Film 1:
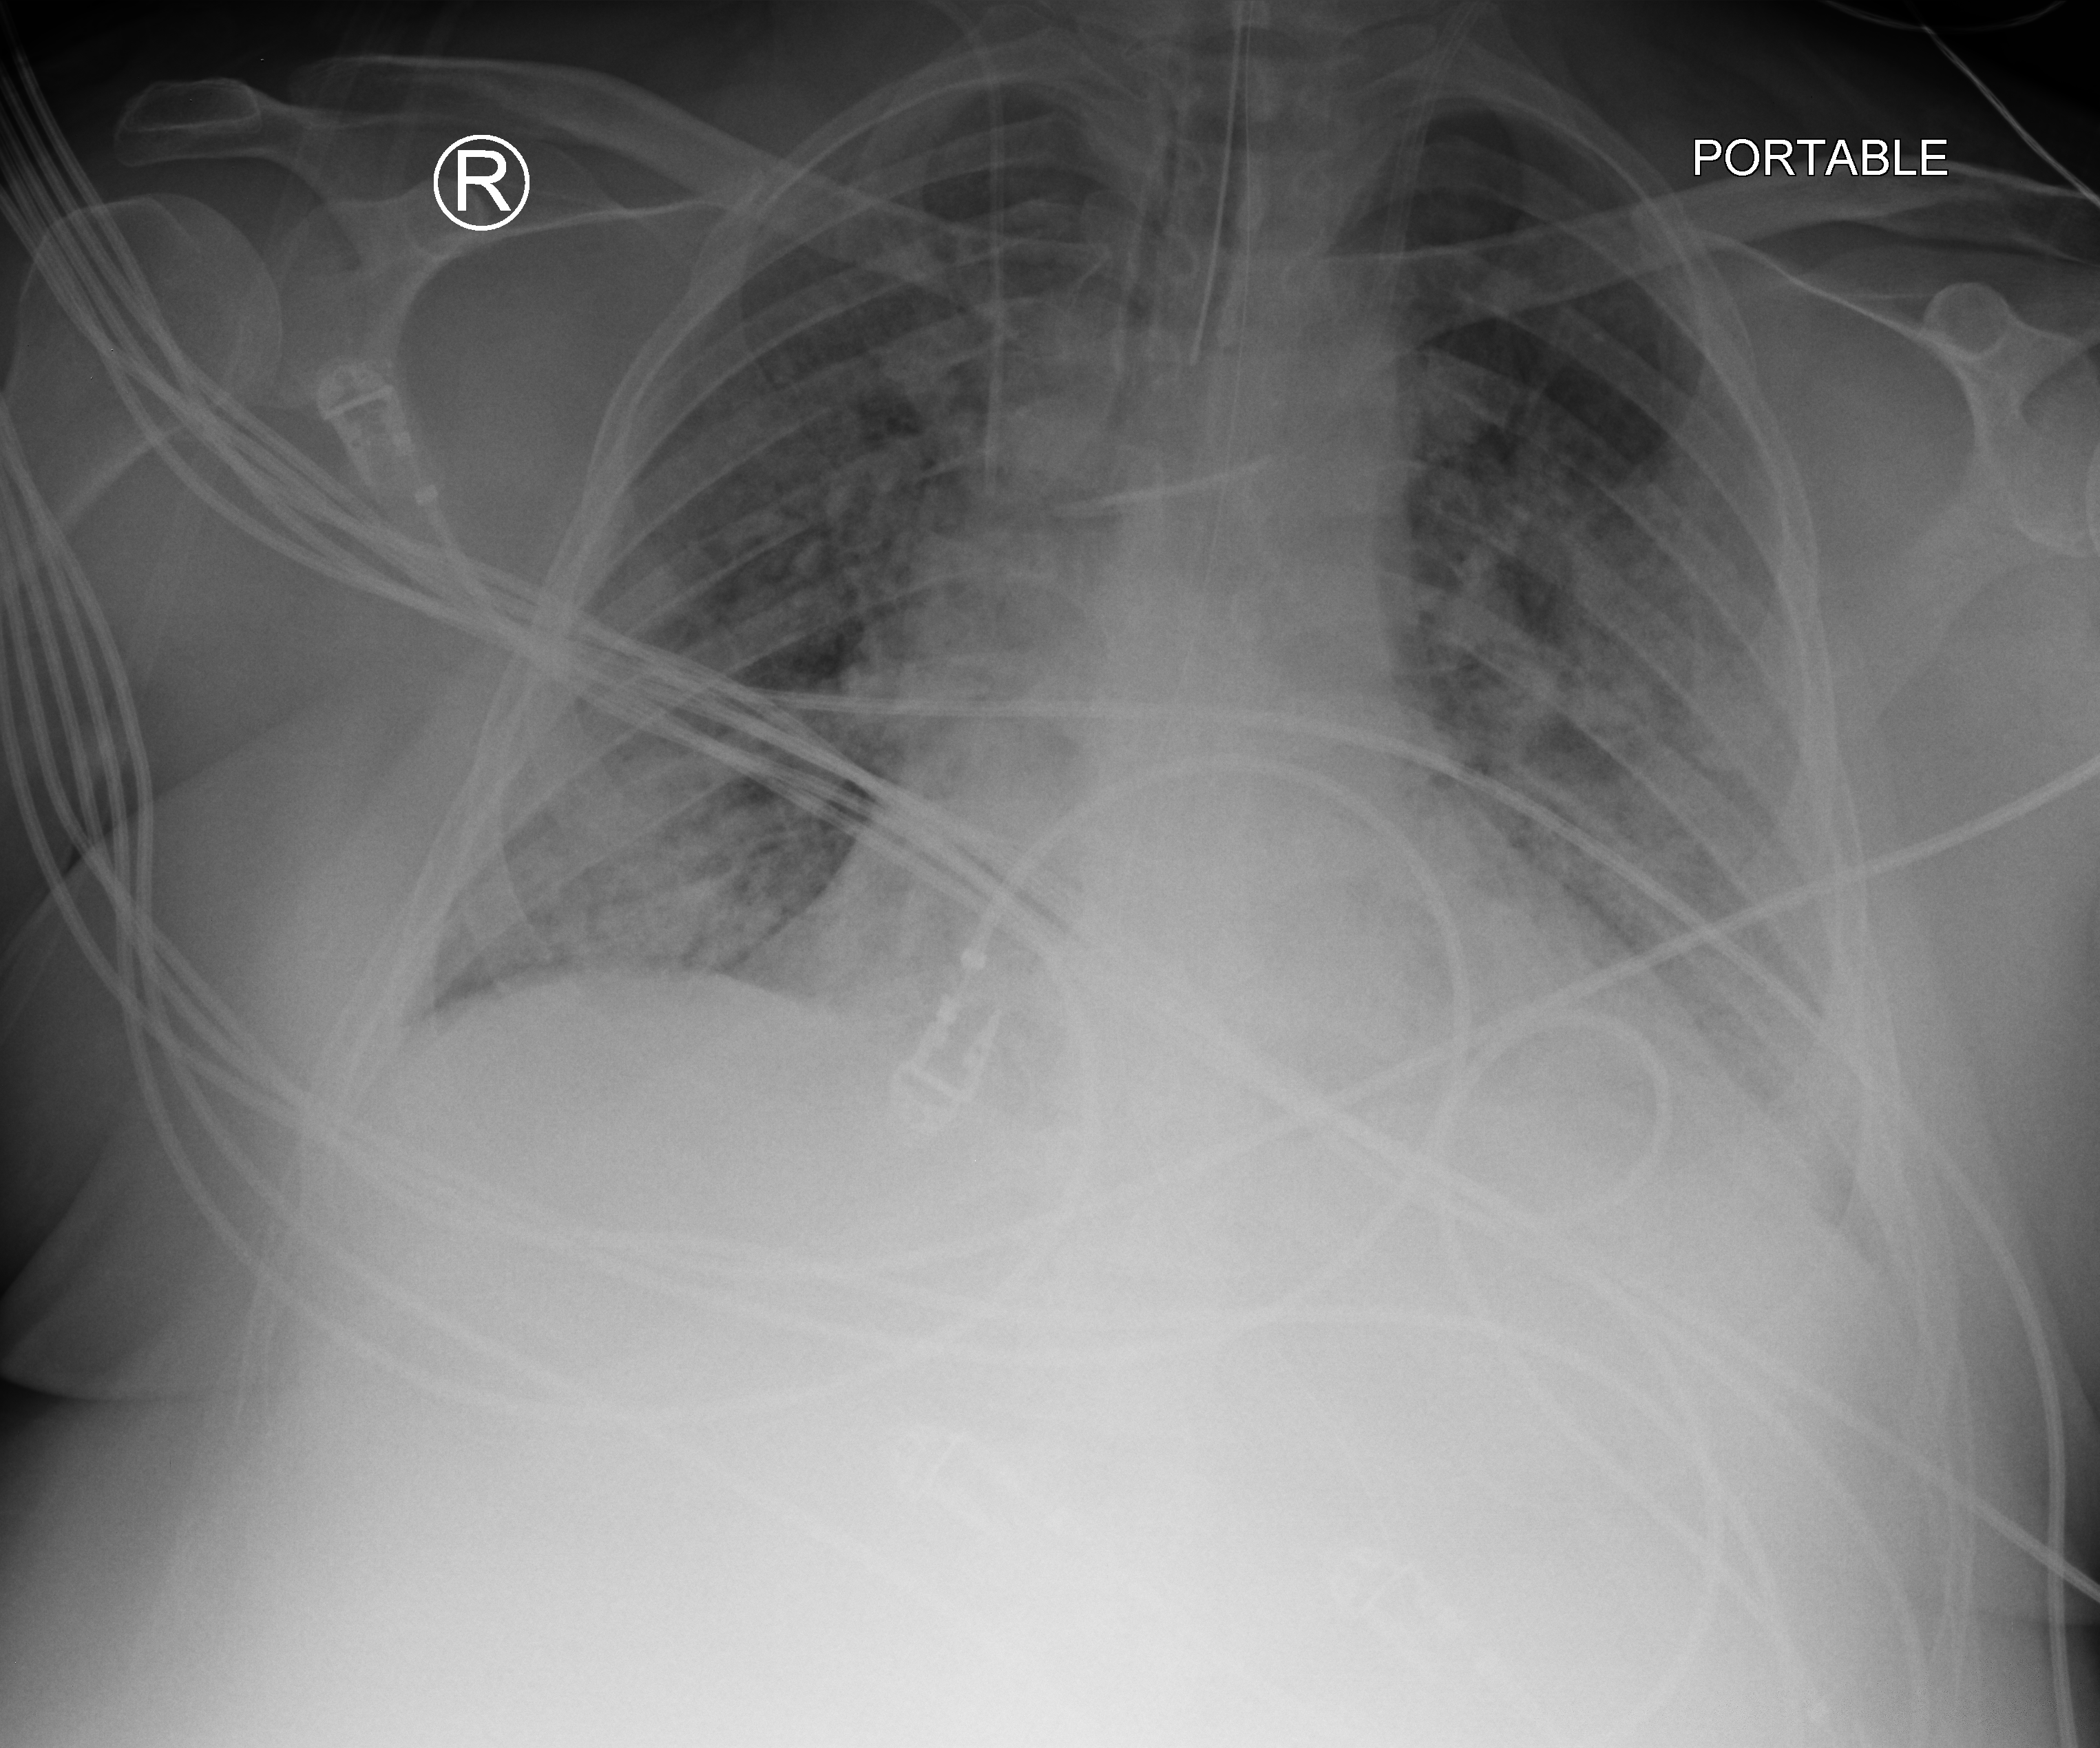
Frontal chest film.
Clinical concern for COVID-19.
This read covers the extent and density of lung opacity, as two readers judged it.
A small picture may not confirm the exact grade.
Right lung: mixed opacity, mostly ground-glass, involving 51–100% (readers differ). Left lung: mixed opacity, mostly ground-glass, involving 51–75%.
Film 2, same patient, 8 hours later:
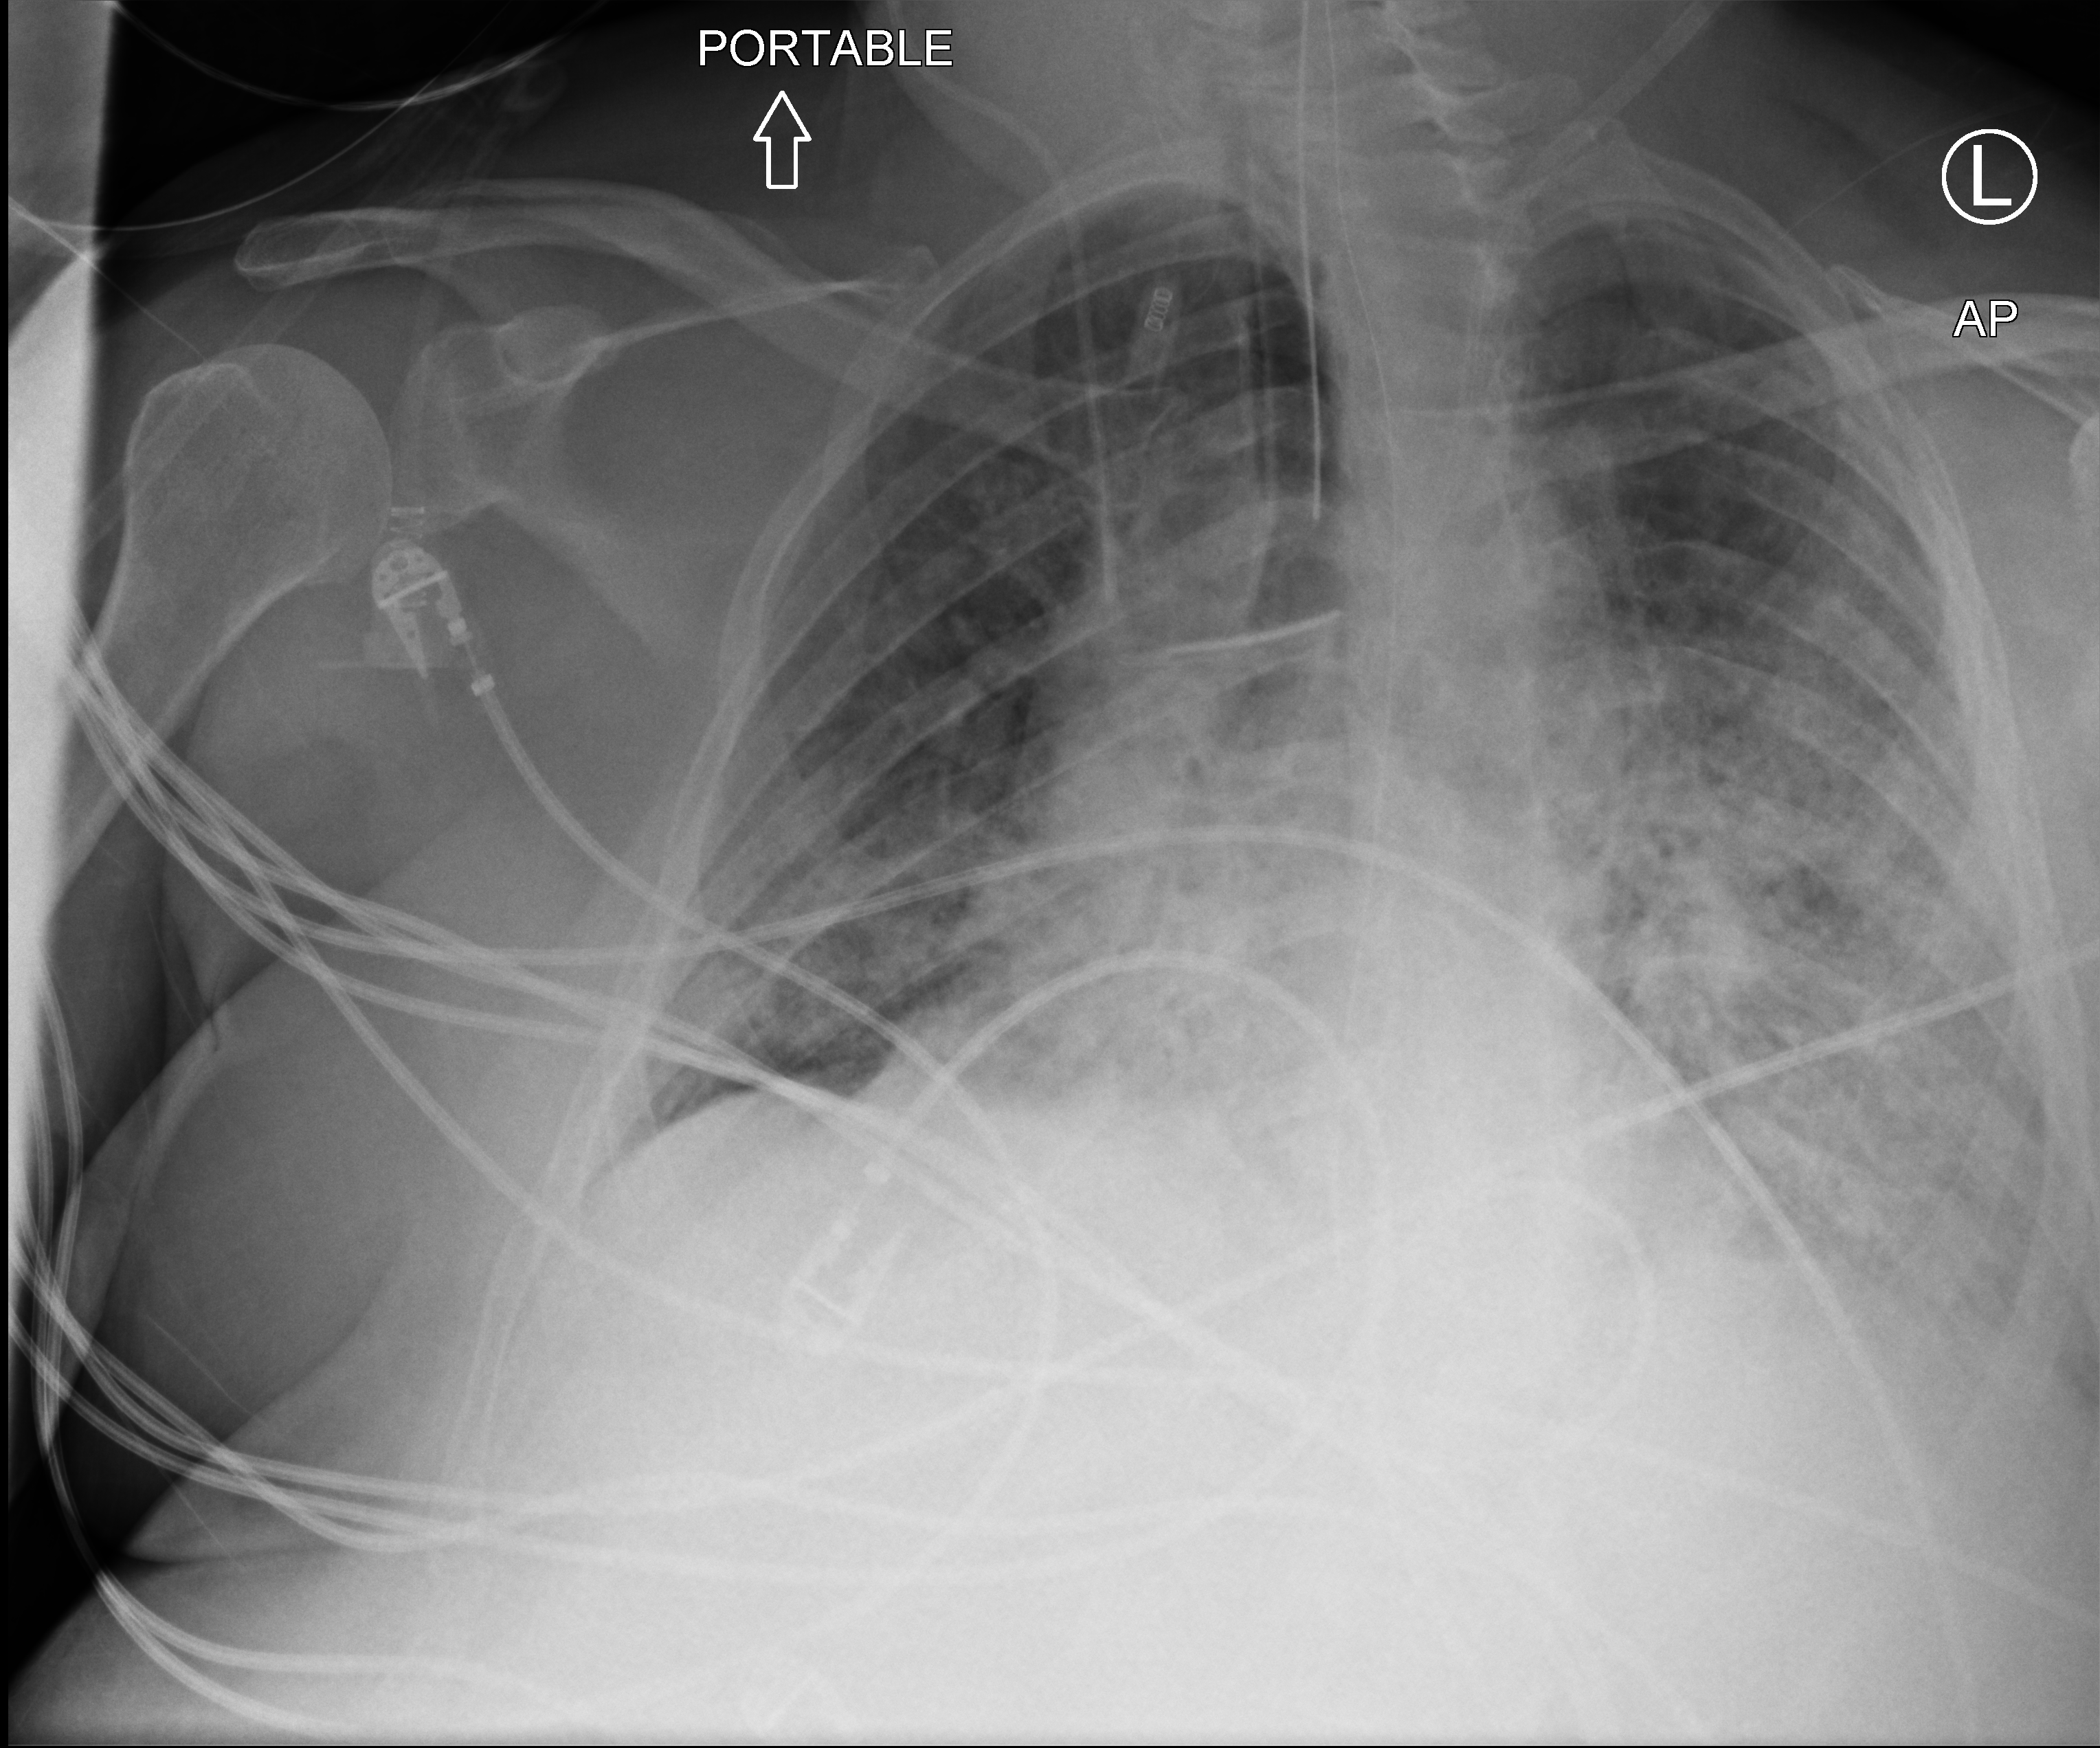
Right lung: one reader saw ground-glass opacity, involving 25–50%; the other saw mixed opacity, mostly ground-glass, involving 25–50%. Left lung: mixed opacity, mostly ground-glass, involving 51–75%.
From the first film to the last, mean total extent fell from 6.5 to 5 of 8.